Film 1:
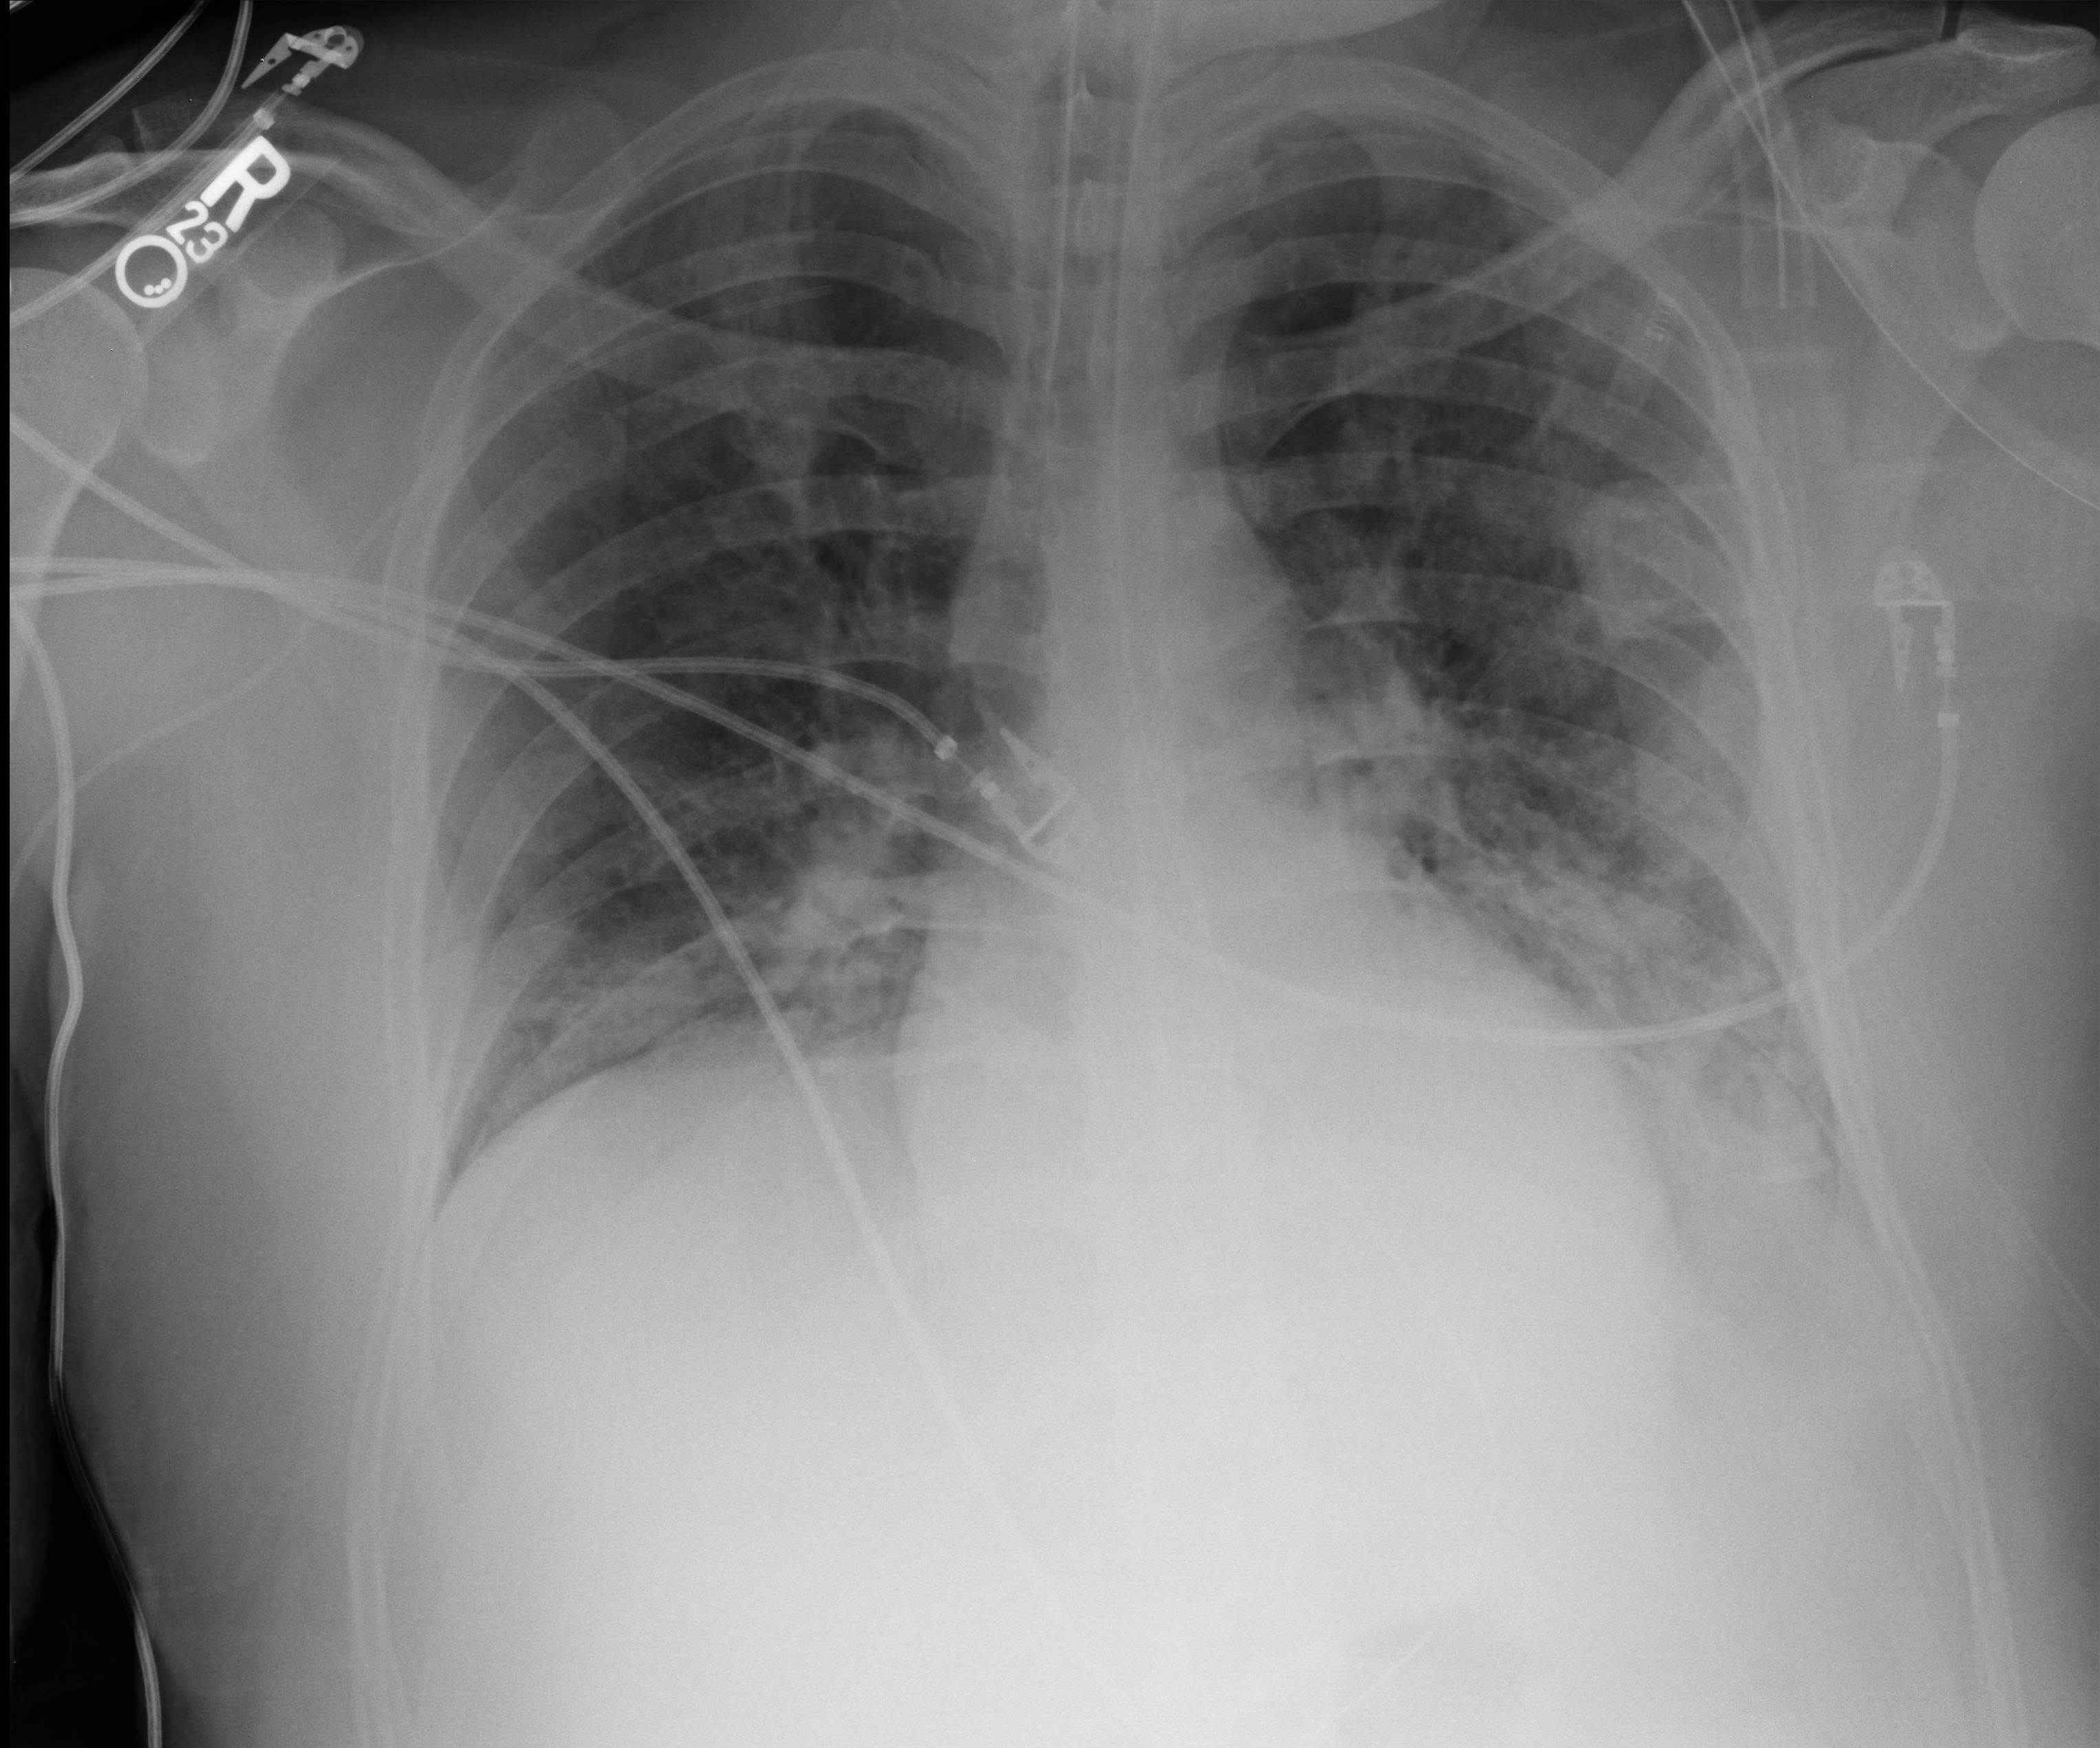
Frontal chest radiograph.
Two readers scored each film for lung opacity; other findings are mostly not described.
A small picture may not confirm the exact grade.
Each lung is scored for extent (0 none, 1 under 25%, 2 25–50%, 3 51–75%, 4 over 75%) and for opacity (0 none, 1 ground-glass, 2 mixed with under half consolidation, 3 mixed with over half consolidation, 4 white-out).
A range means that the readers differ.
Right lung extent 1, opacity 1; left lung extent 2, opacity 2. Mean totals: extent 3 of 8, opacity 3 of 8.
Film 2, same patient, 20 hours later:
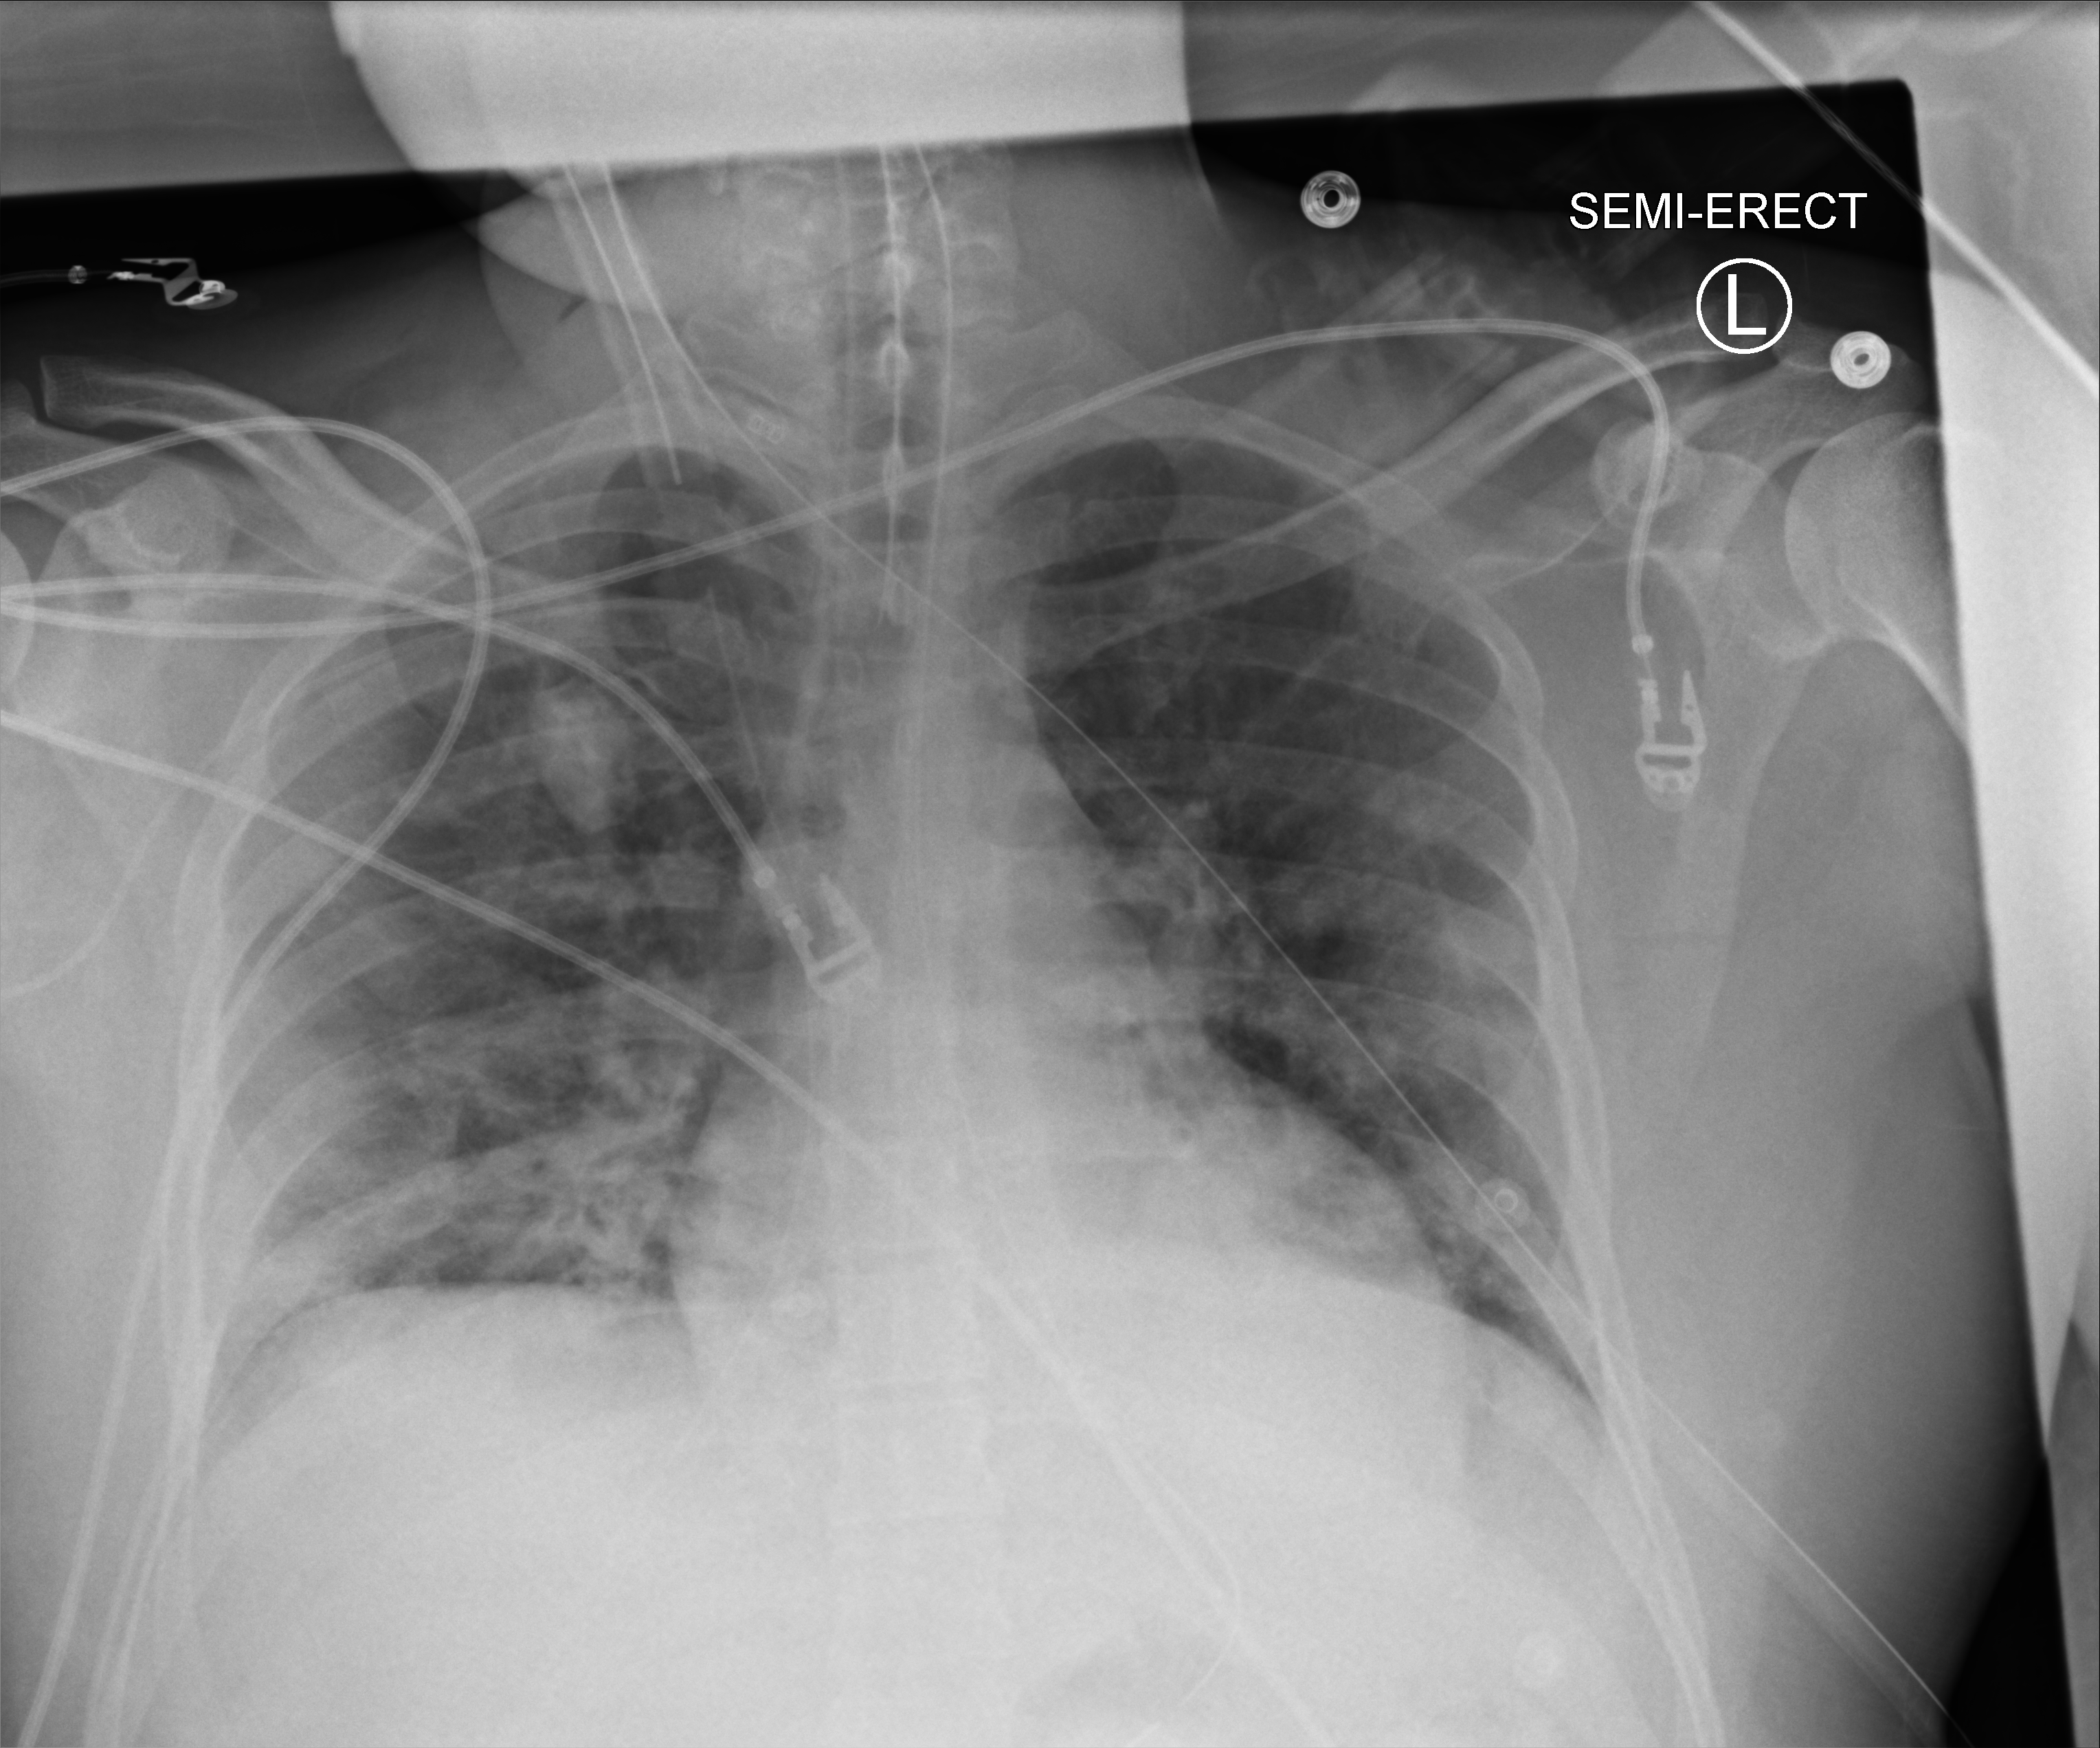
Right lung extent 2, opacity 1–2; left lung extent 1–2, opacity 2. Mean totals: extent 3.5 of 8, opacity 3.5 of 8.
From the first film to the last, mean total extent rose from 3 to 3.5 of 8.